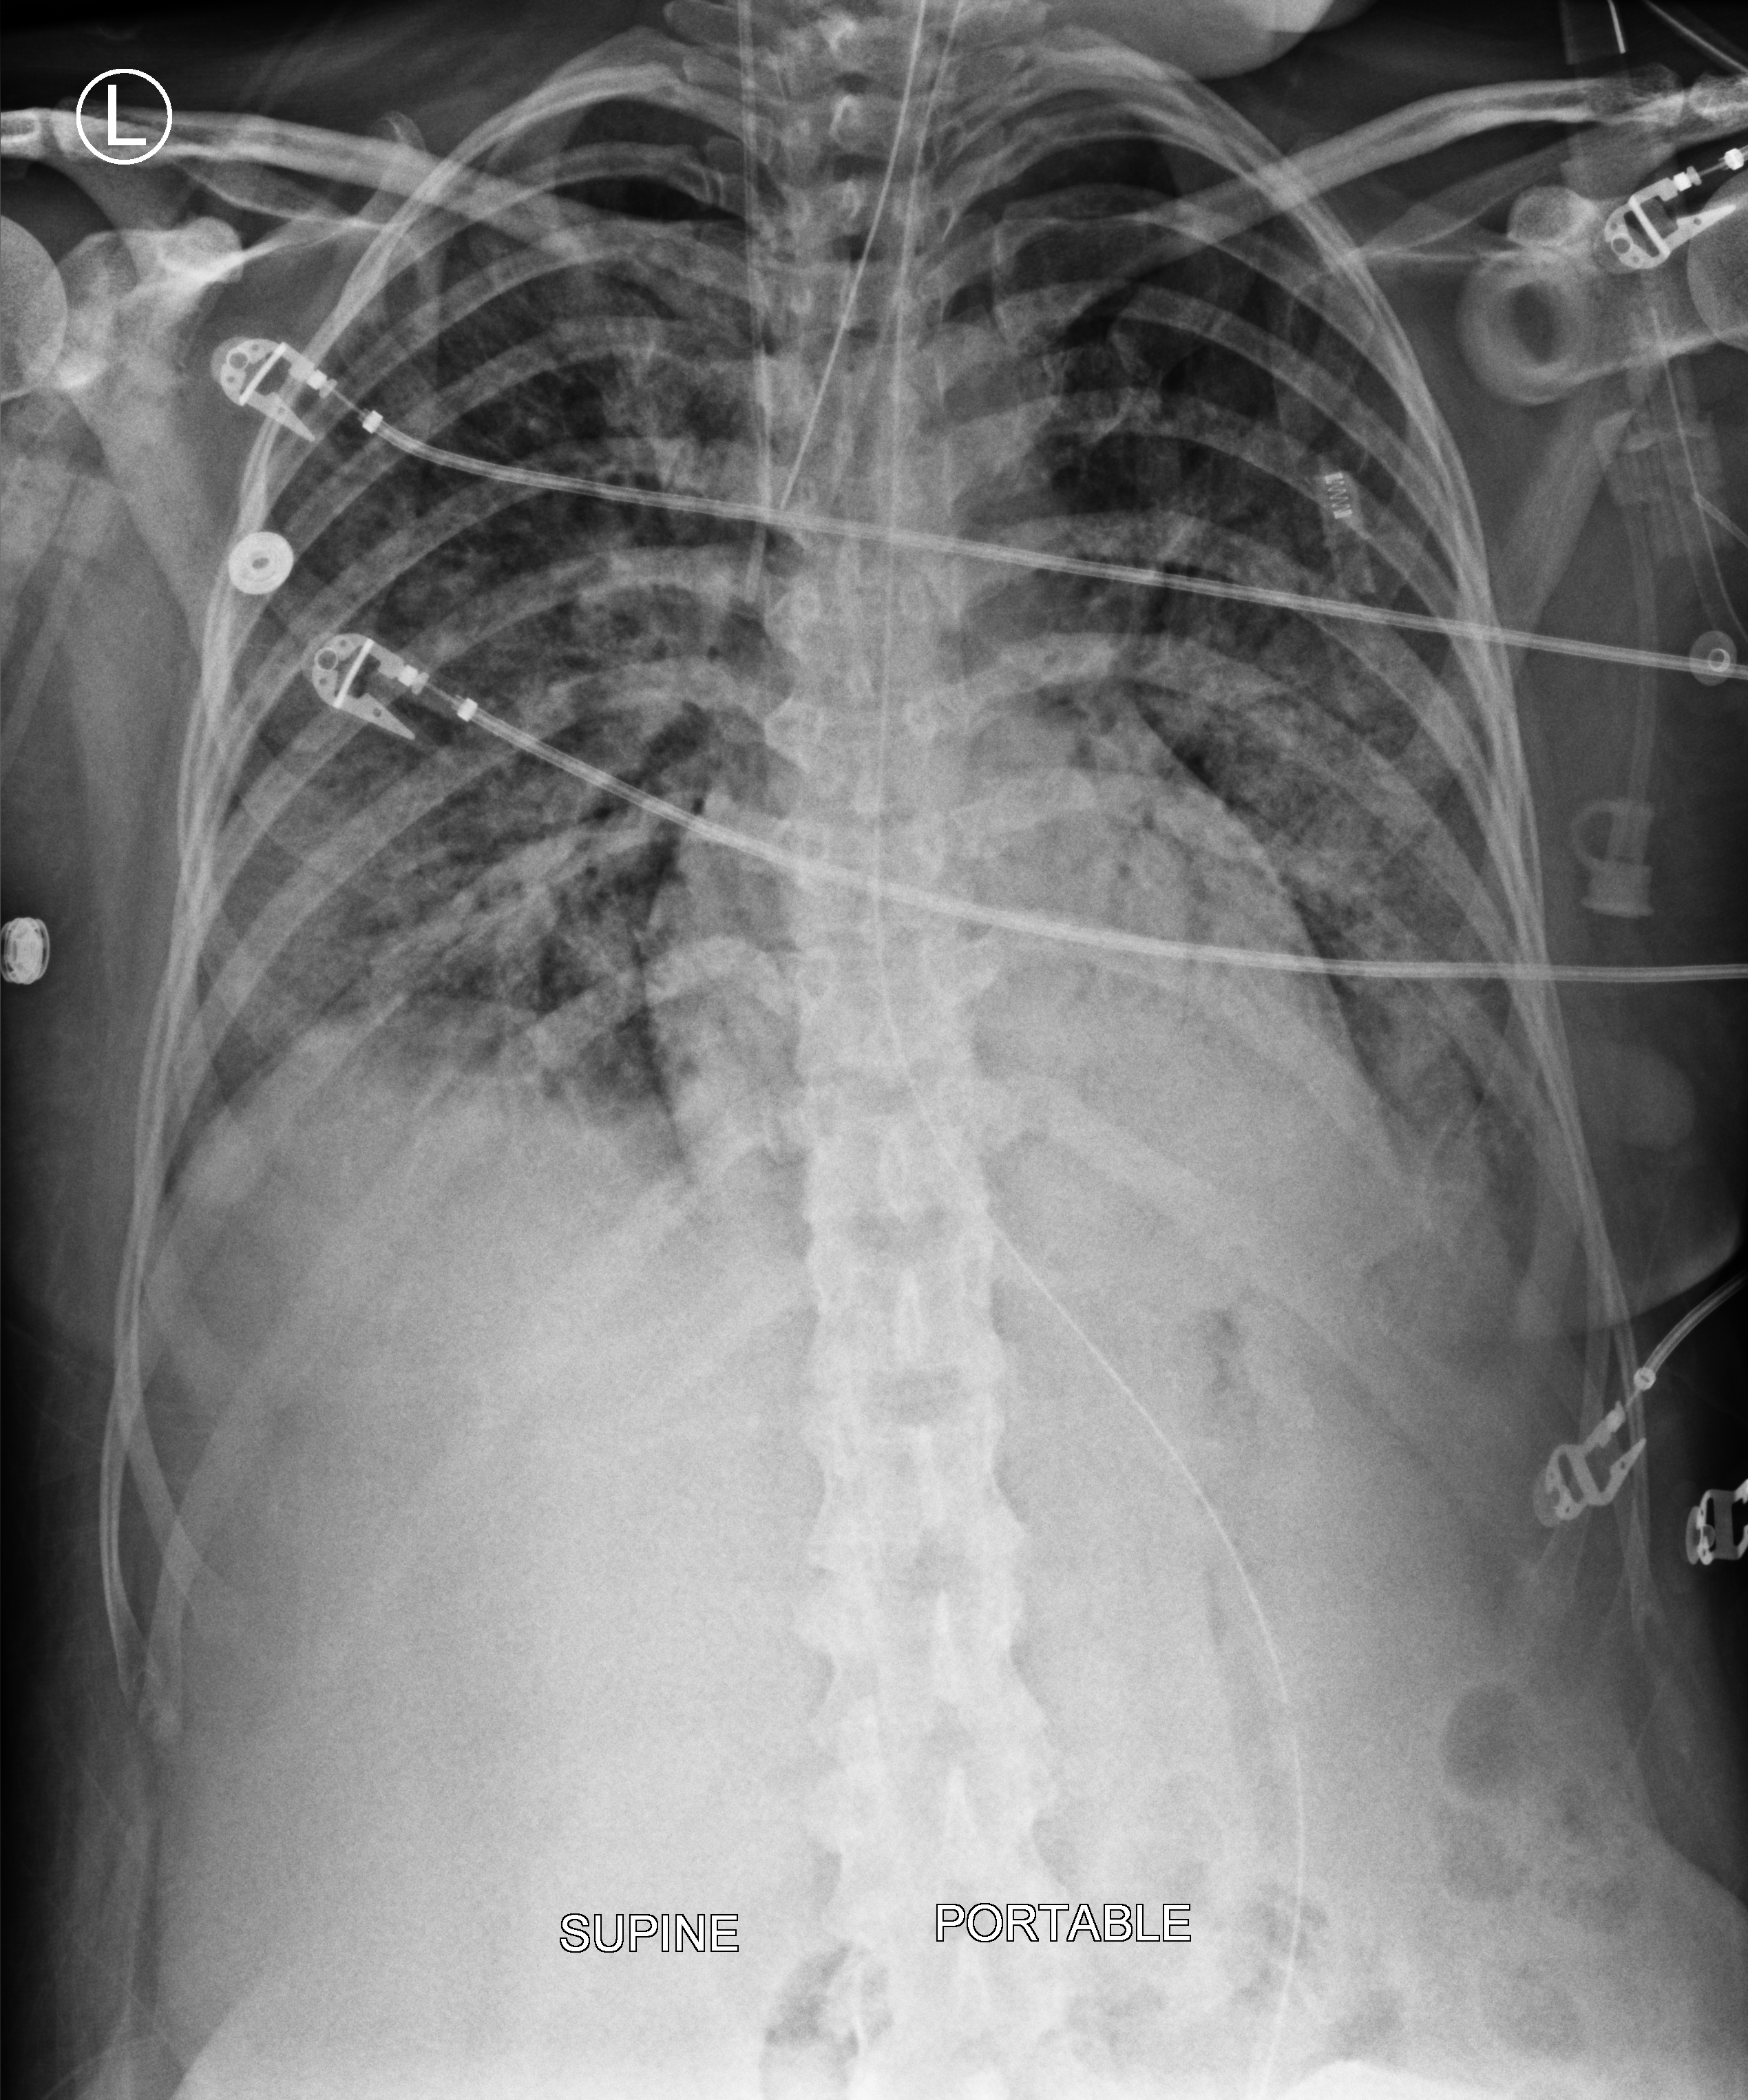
Frontal chest film.
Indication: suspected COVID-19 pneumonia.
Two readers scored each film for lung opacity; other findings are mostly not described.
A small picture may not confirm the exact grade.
Right lung: mixed opacity, mostly ground-glass, involving over 75%. Left lung: mixed opacity, mostly ground-glass, involving 51–75%.